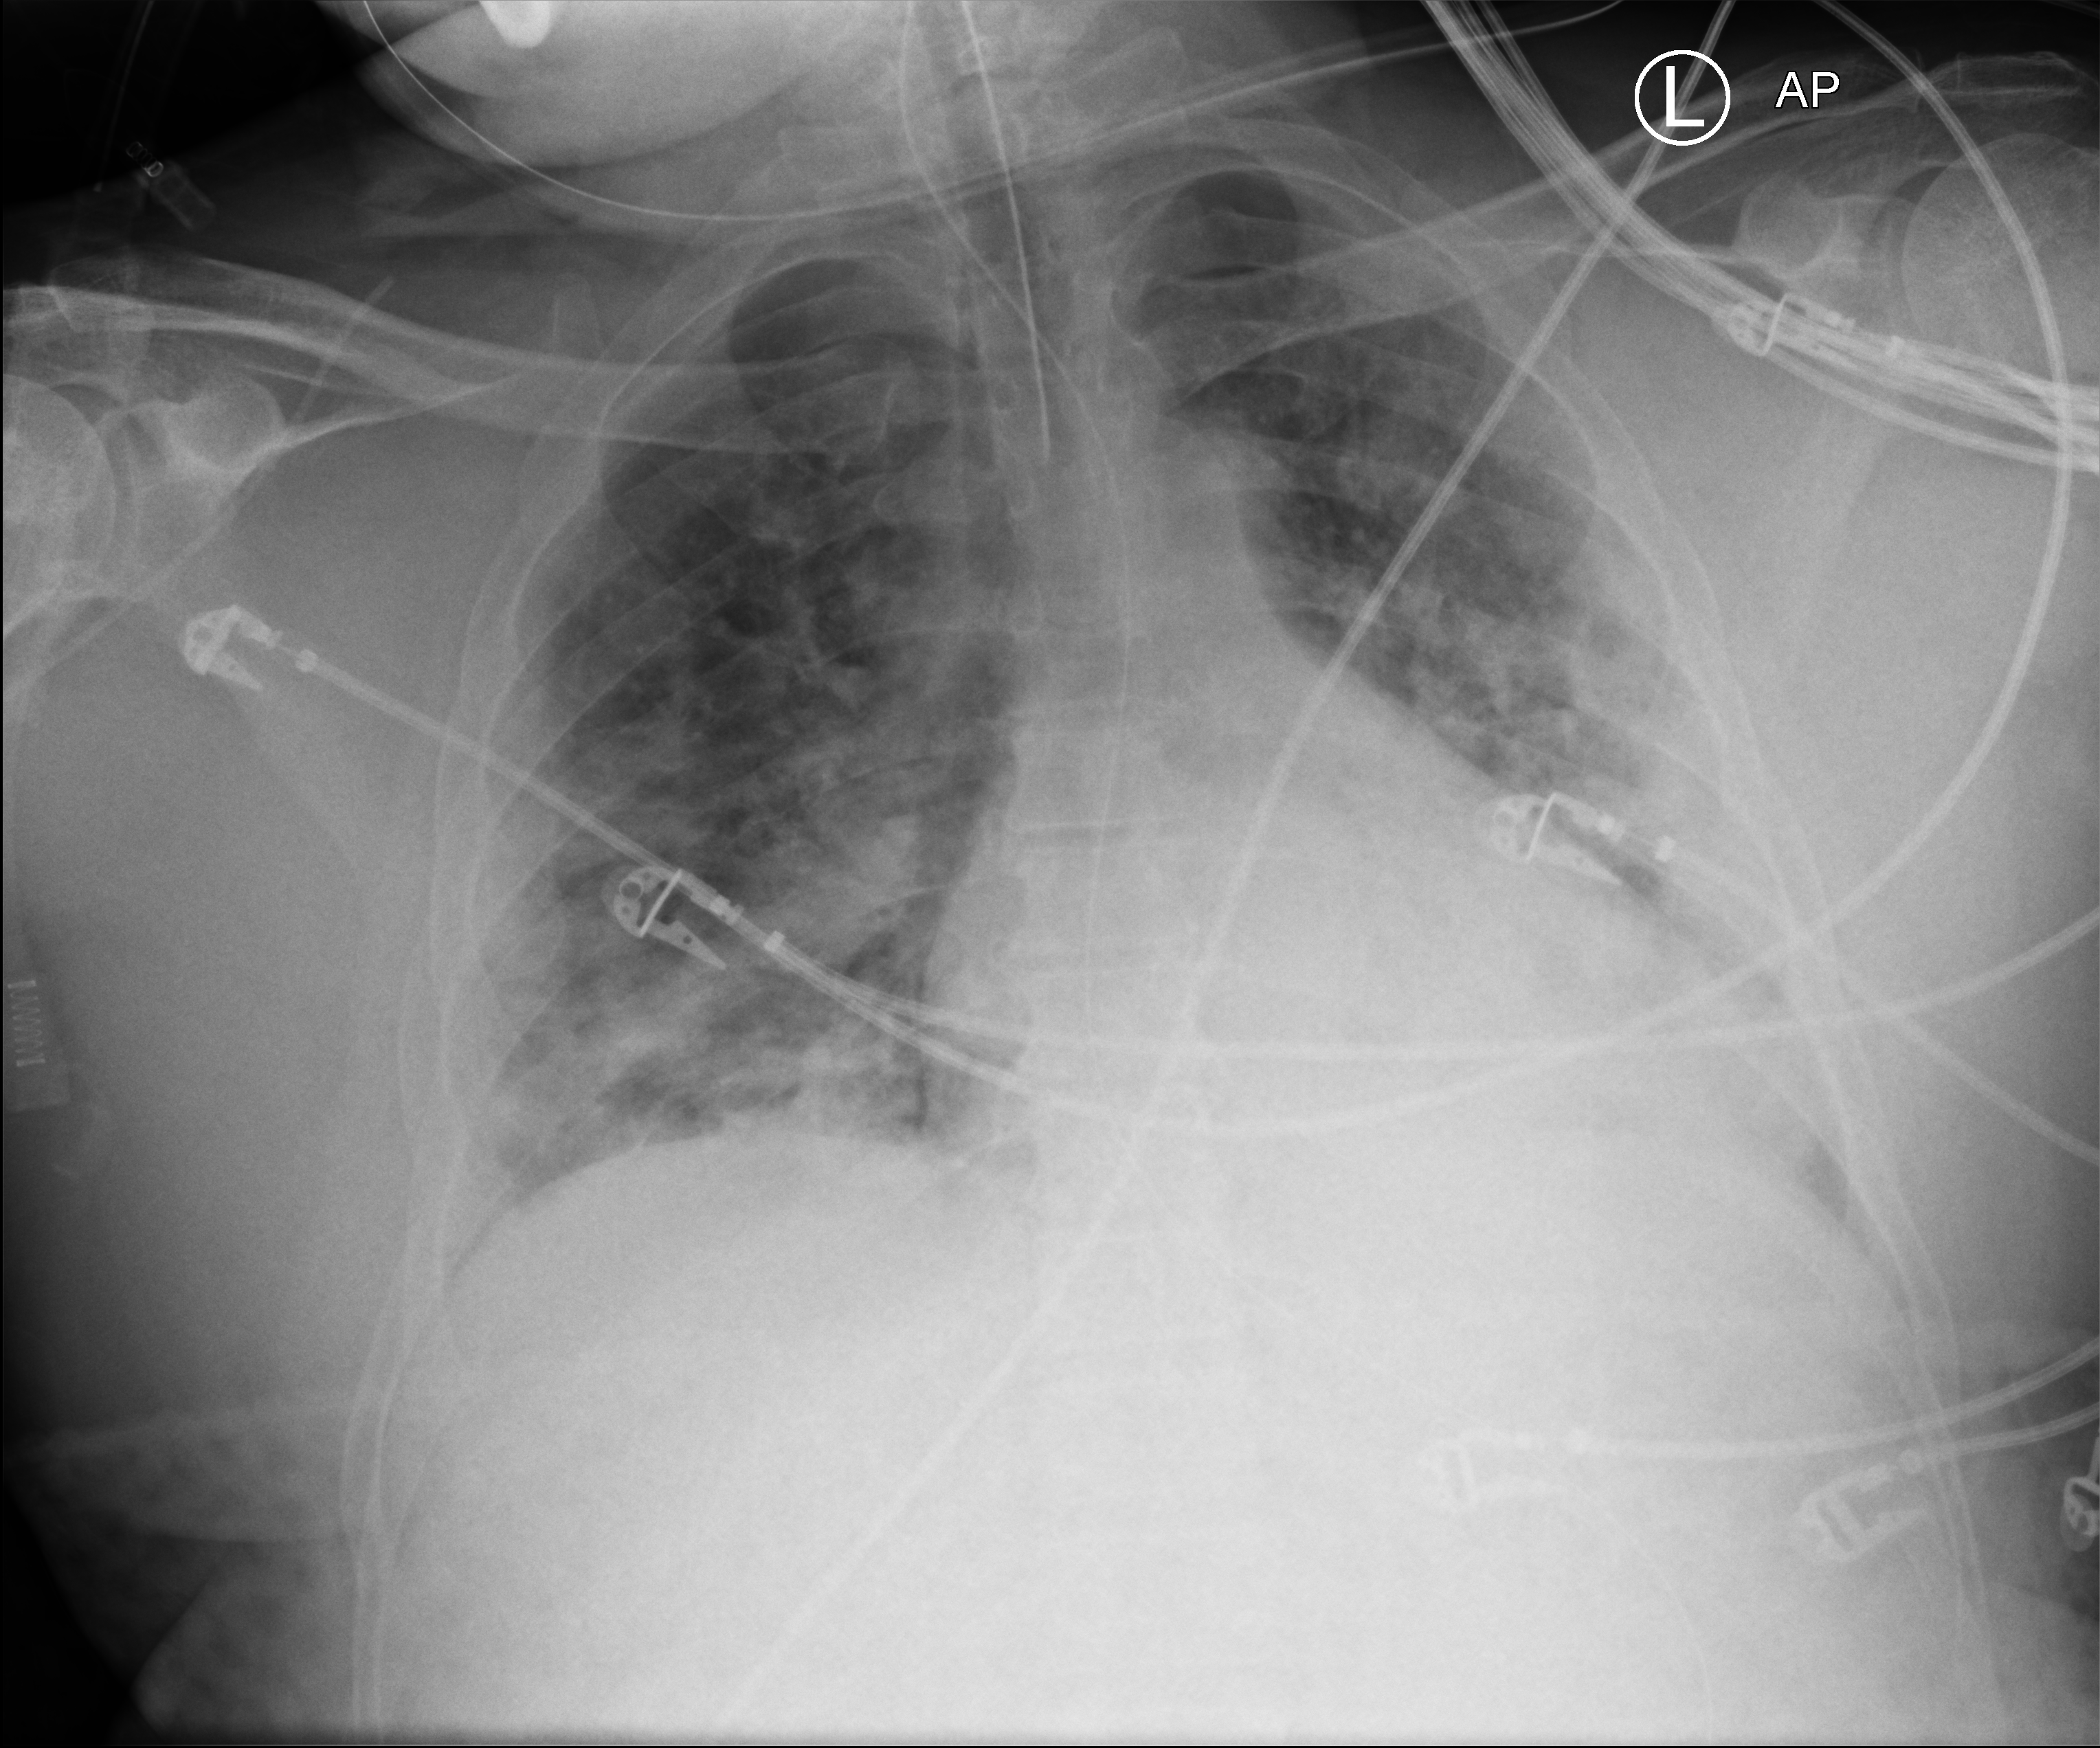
Frontal chest film.
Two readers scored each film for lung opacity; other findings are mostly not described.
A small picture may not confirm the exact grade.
Right lung: mixed opacity, mostly ground-glass, involving over 75%. Left lung: mixed opacity, mostly ground-glass, involving over 75%.